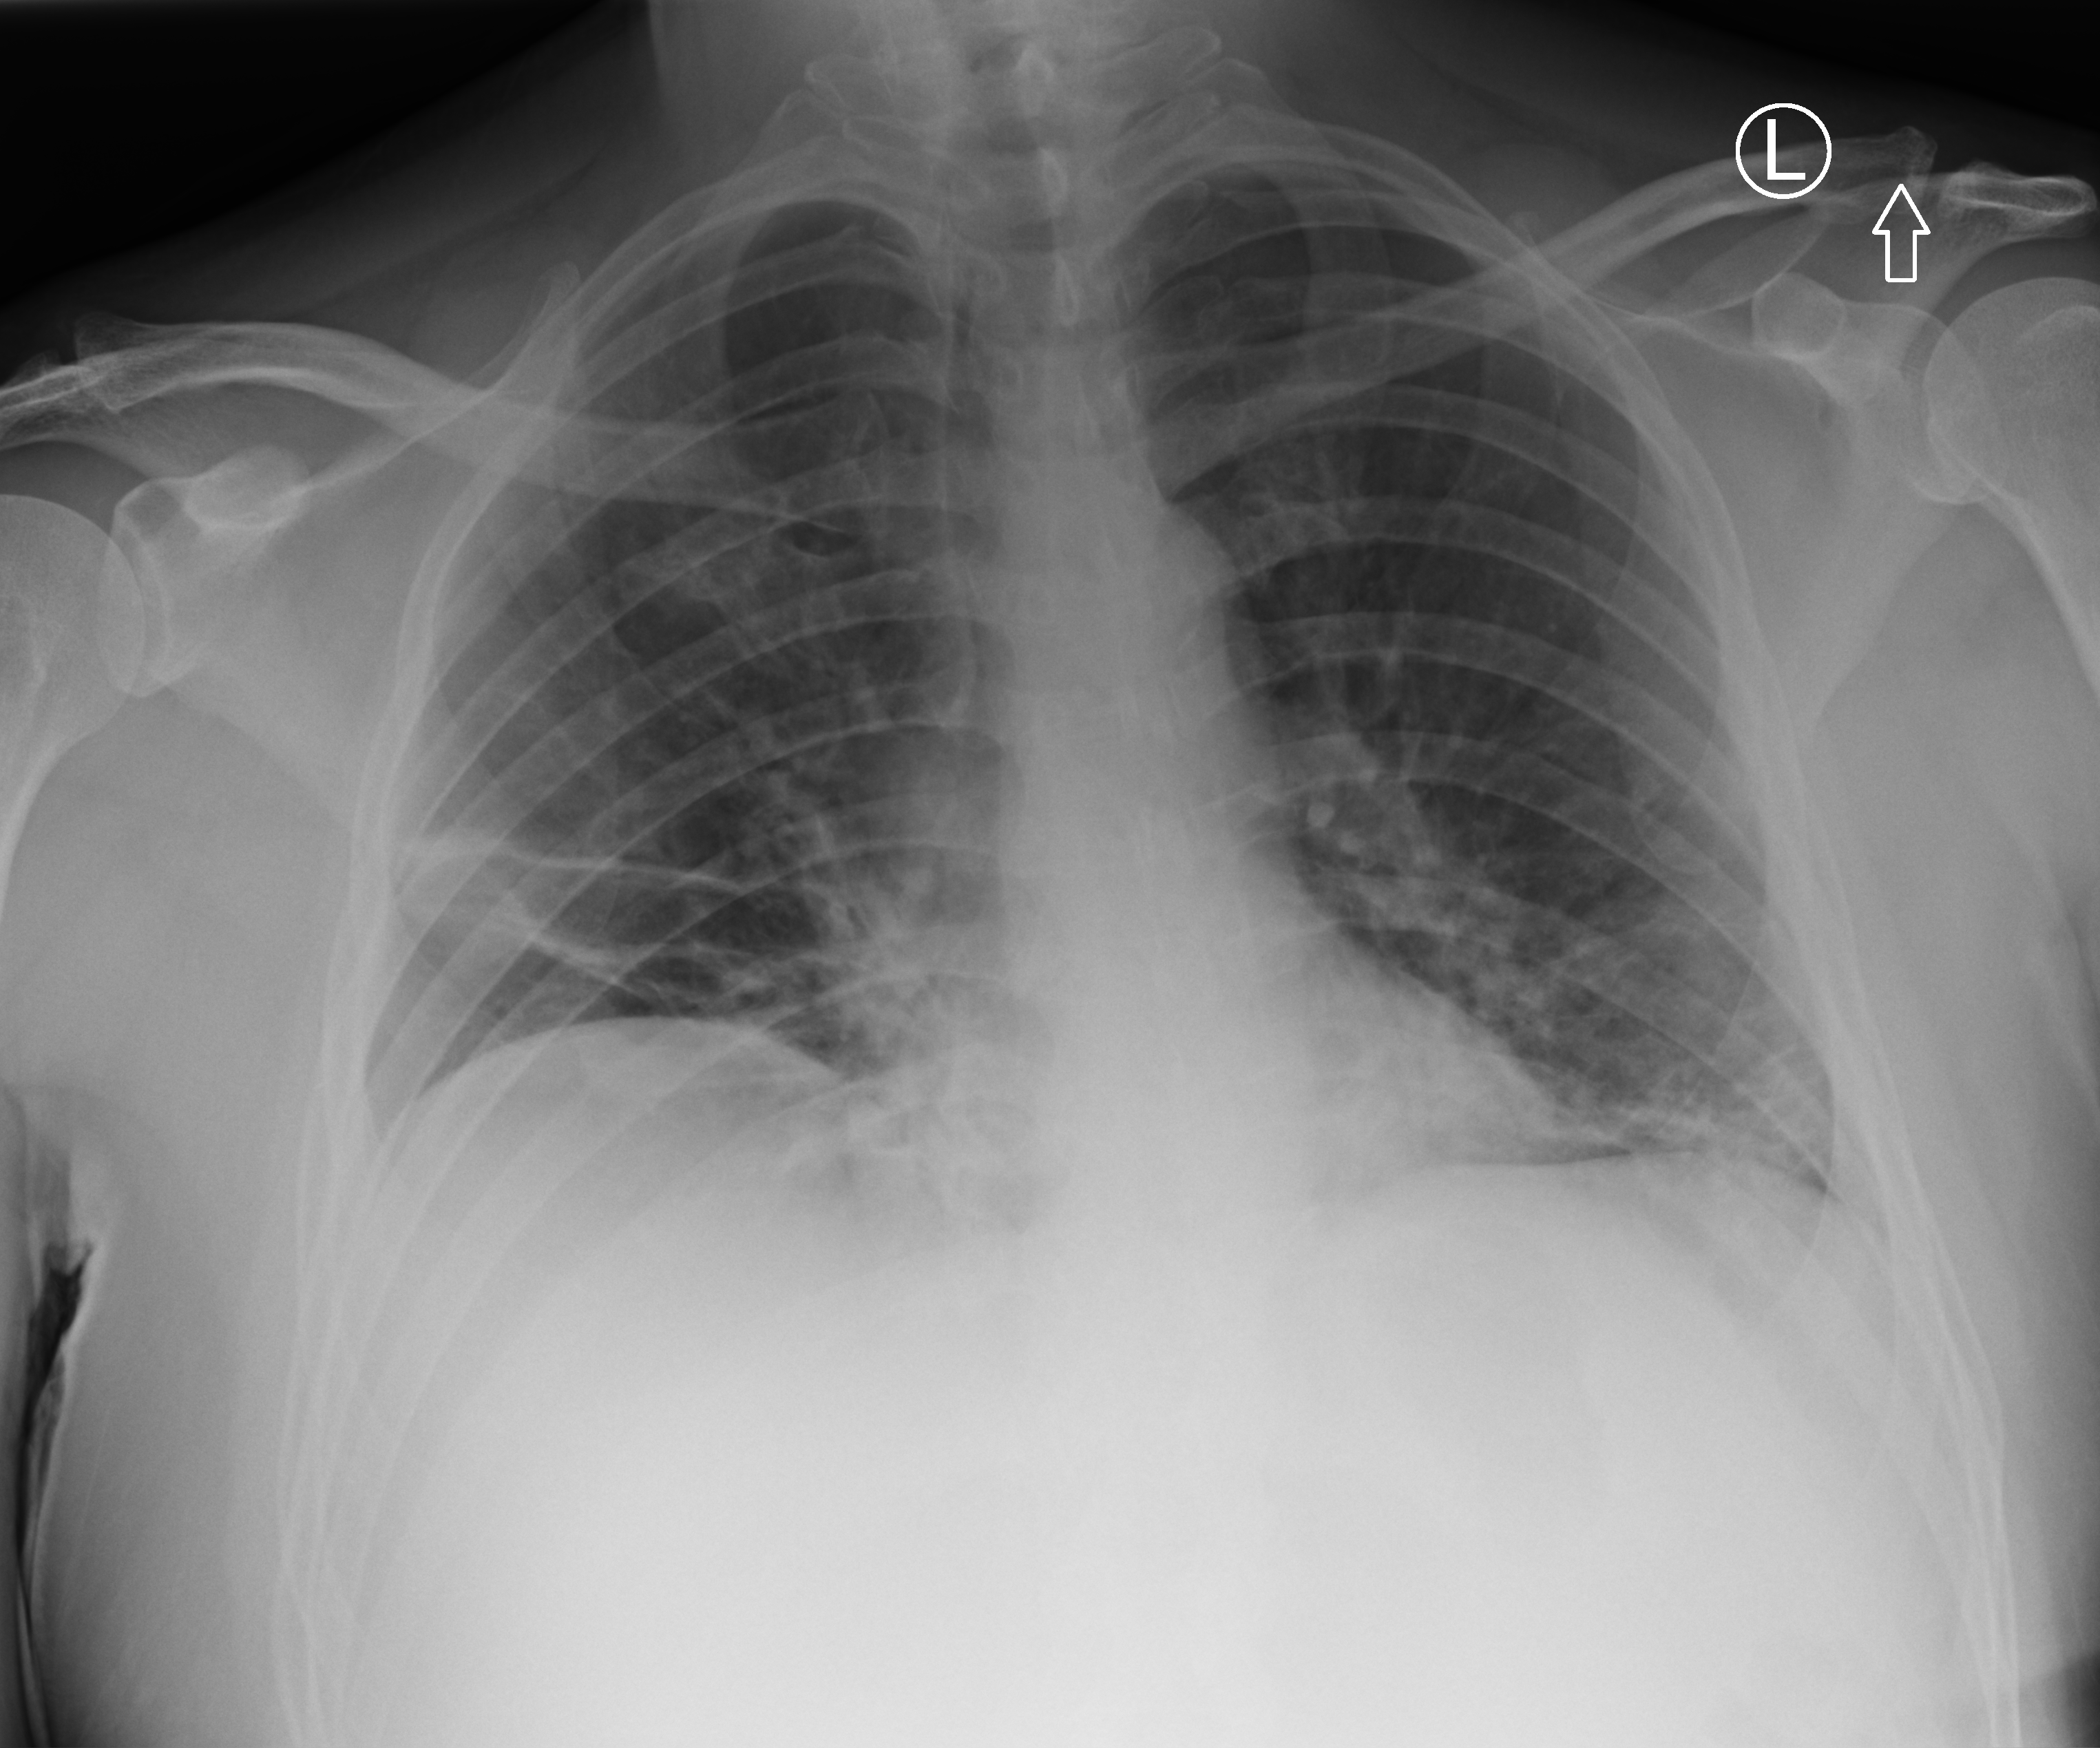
Frontal chest radiograph.
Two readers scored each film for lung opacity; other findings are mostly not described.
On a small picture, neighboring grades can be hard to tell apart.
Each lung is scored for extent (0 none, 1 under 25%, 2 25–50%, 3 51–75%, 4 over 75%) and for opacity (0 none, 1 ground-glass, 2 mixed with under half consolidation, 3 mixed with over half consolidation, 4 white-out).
Reader 1: extent right 1, left 1 (total 2); opacity right 2, left 2 (total 4).
Reader 2: extent right 0, left 1 (total 1); opacity right 0, left 2 (total 2).